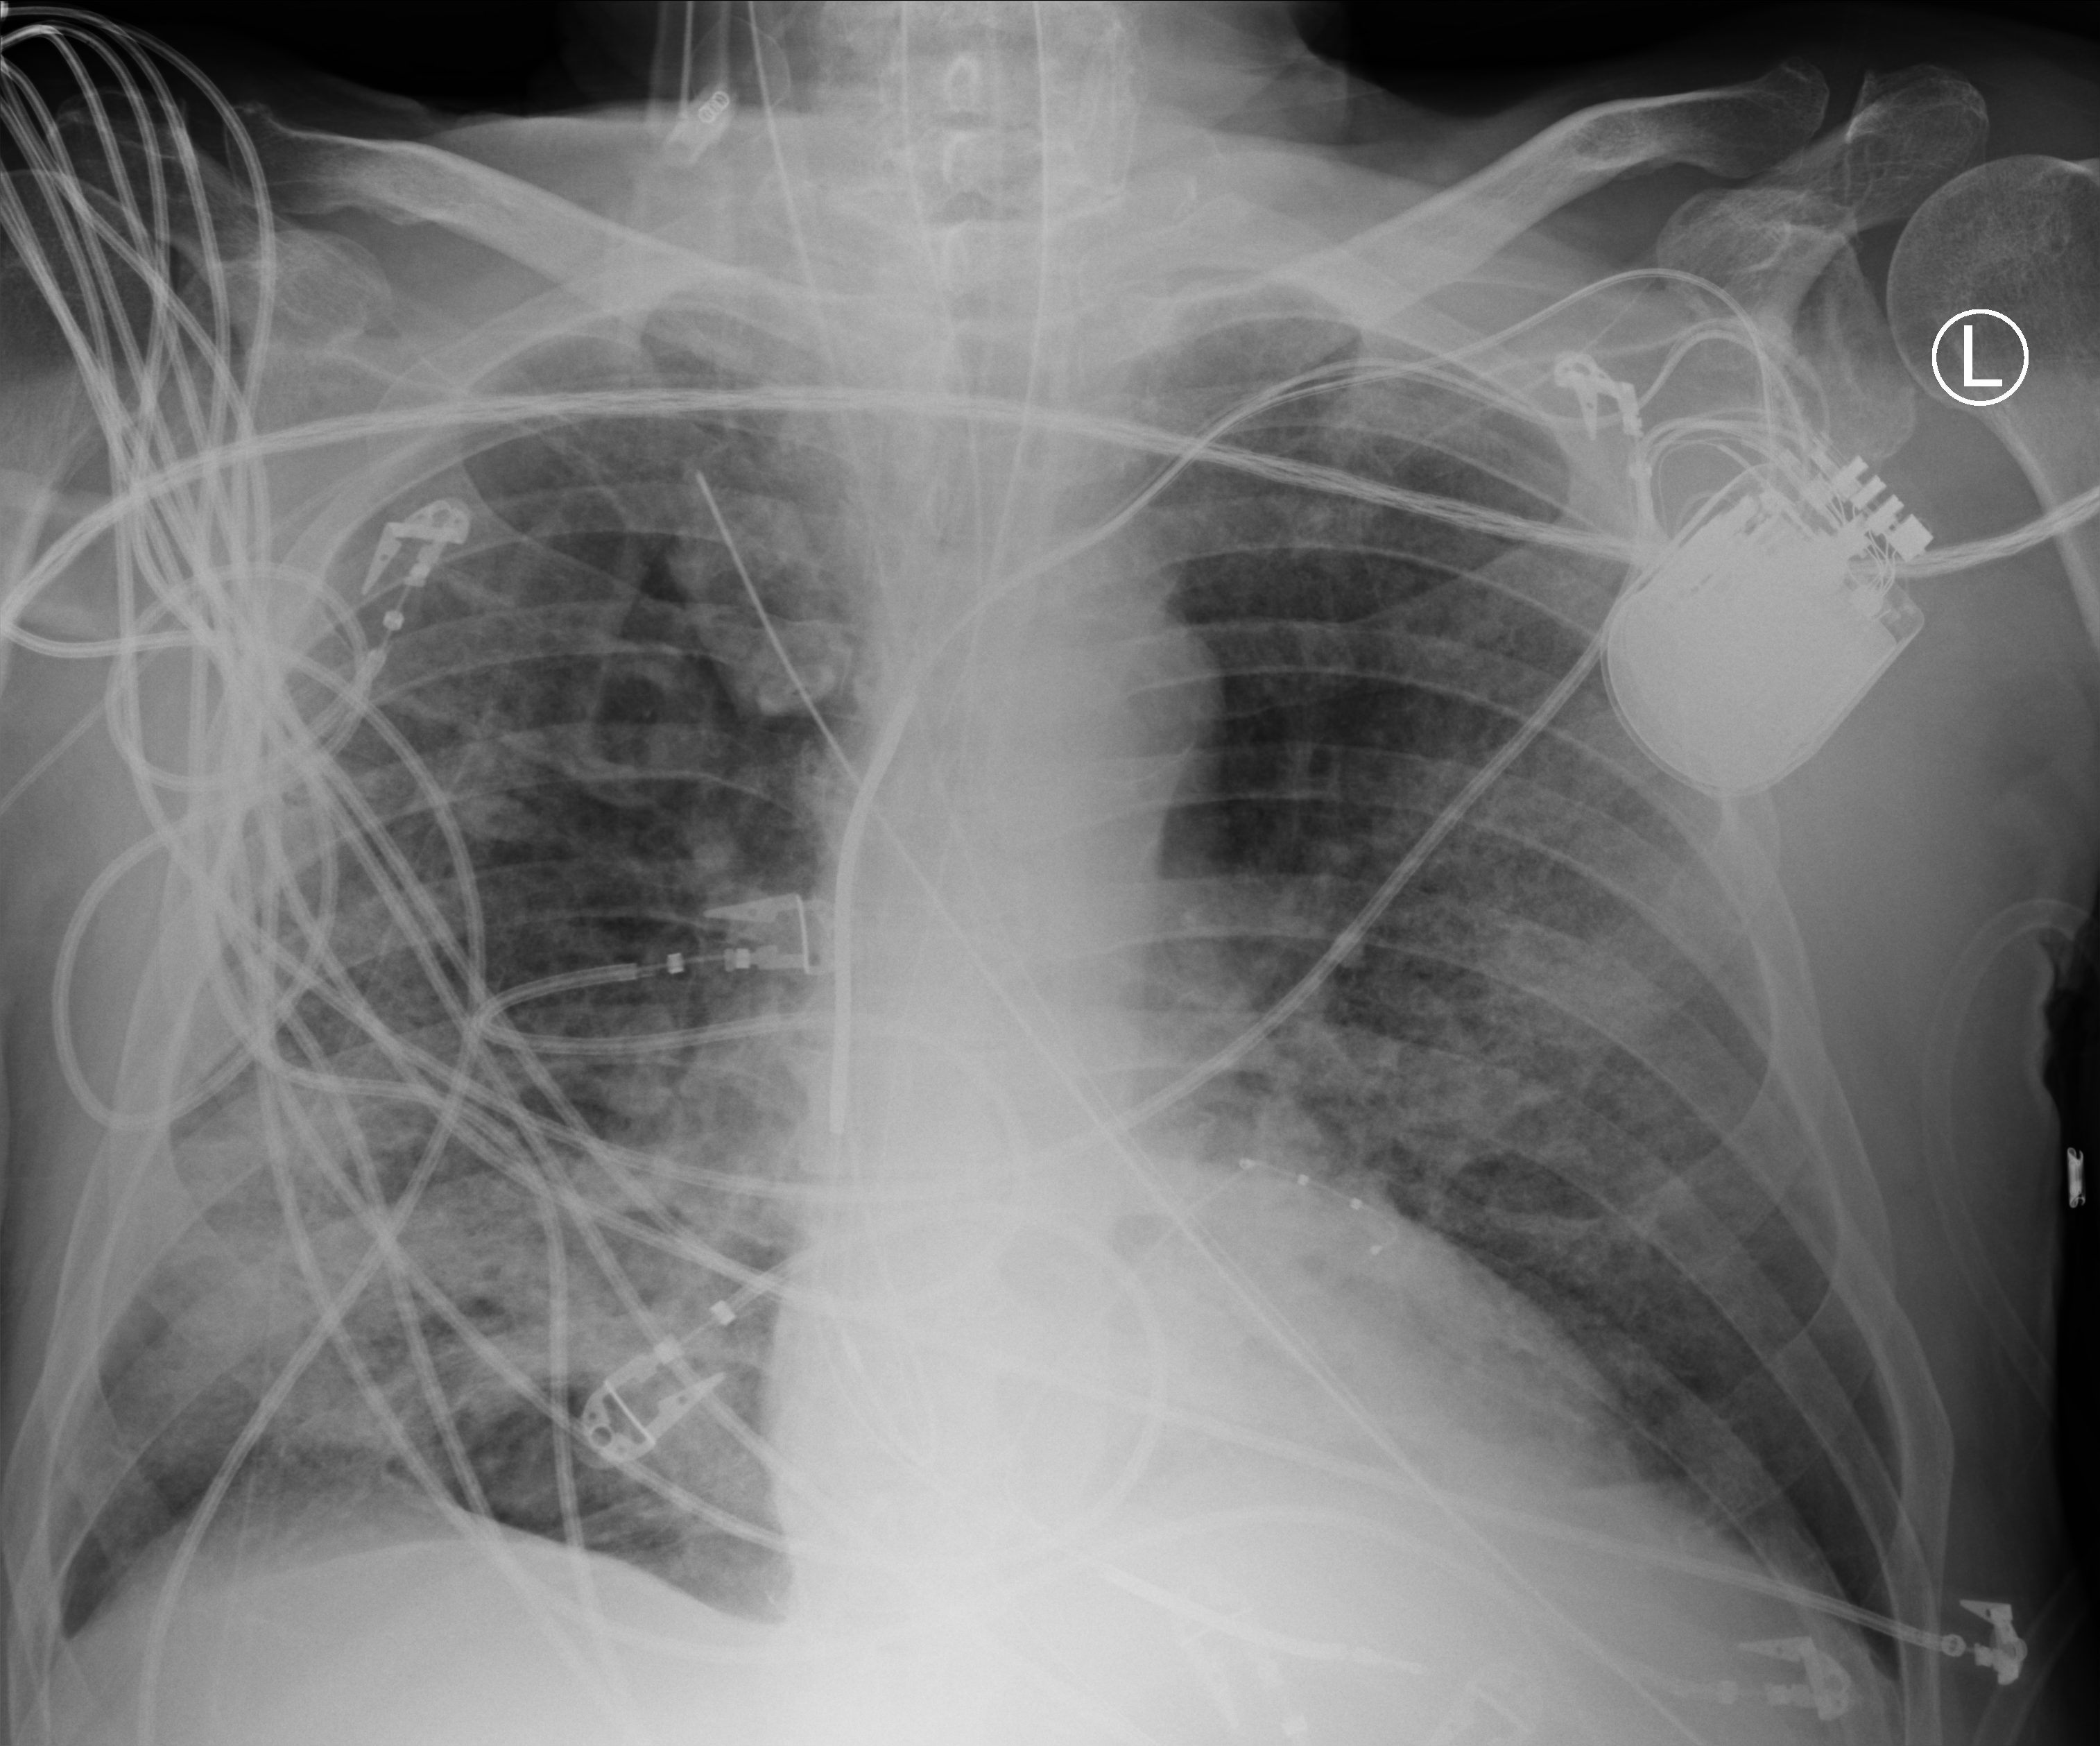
Chest X-ray, frontal view.
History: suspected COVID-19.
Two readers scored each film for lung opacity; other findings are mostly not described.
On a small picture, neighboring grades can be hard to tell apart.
Right lung: mixed opacity, mostly consolidation, involving 25–75% (readers differ). Left lung: mixed opacity, mostly ground-glass, involving 51–75%.